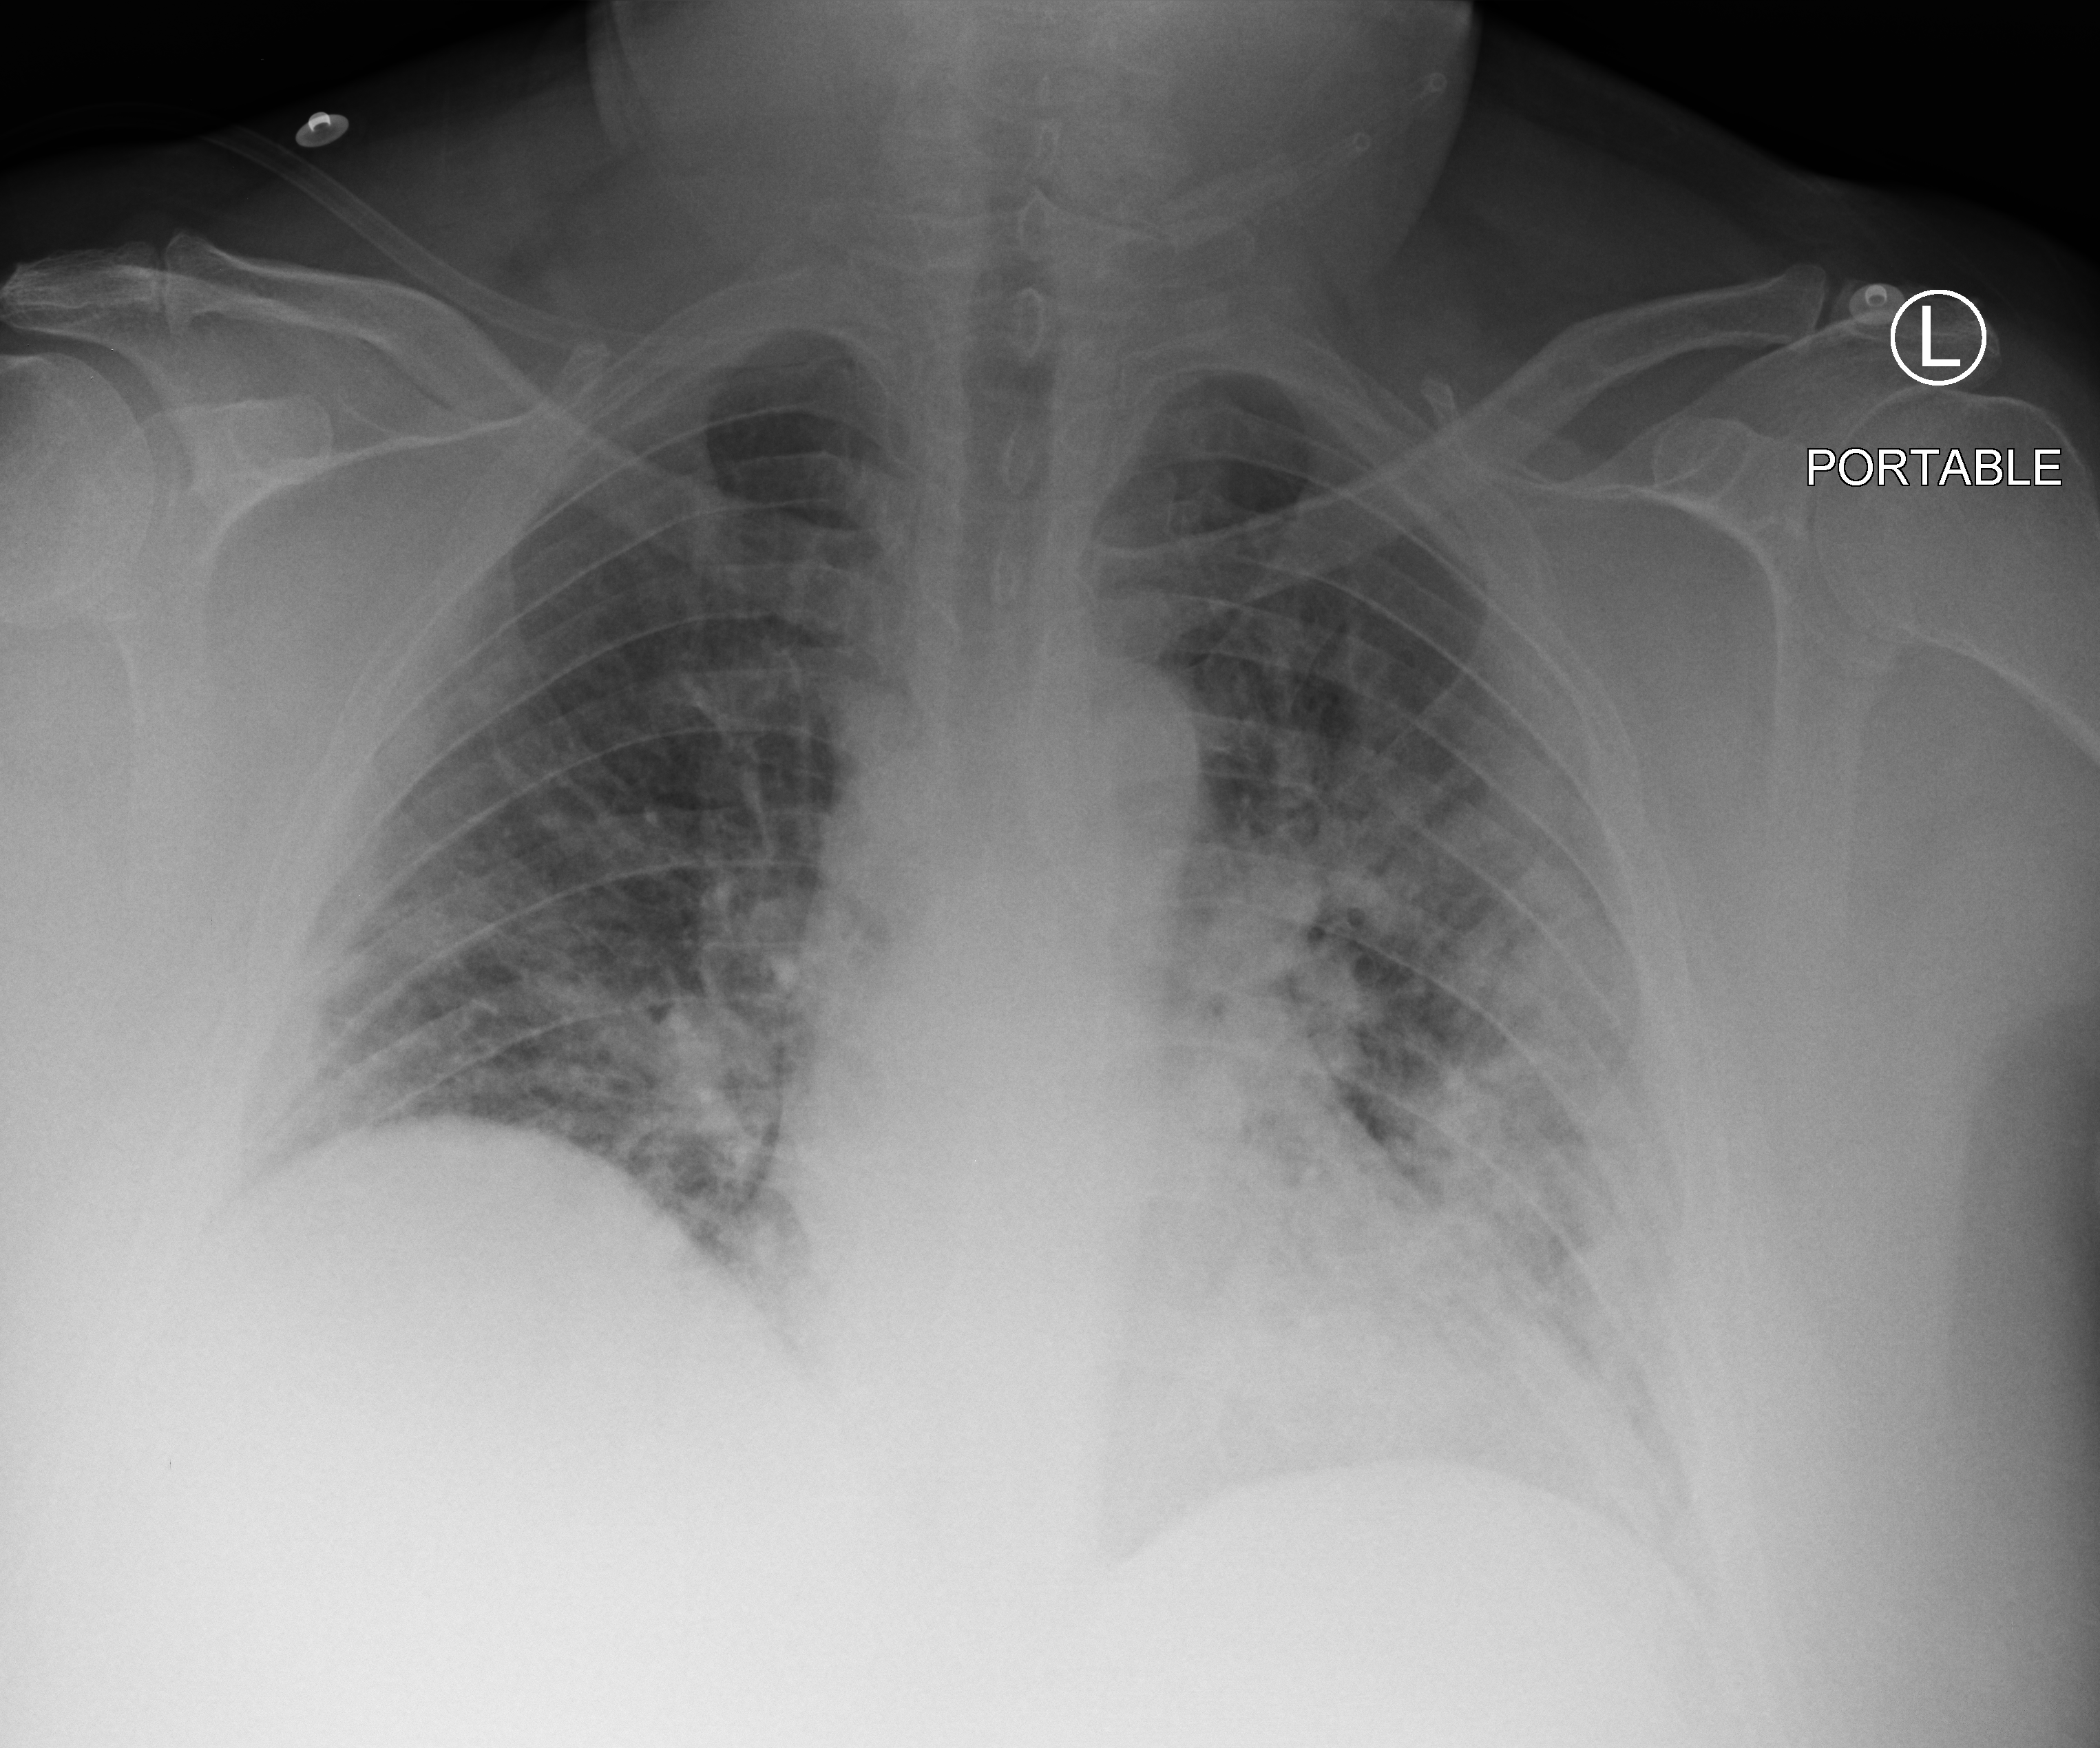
Frontal chest radiograph.
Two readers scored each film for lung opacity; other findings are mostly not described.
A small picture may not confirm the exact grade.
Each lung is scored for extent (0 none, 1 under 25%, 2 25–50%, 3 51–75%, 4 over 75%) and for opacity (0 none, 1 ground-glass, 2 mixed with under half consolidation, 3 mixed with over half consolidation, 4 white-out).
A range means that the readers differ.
Right lung extent 2, opacity 2; left lung extent 3–4, opacity 3. Mean totals: extent 5.5 of 8, opacity 5 of 8.